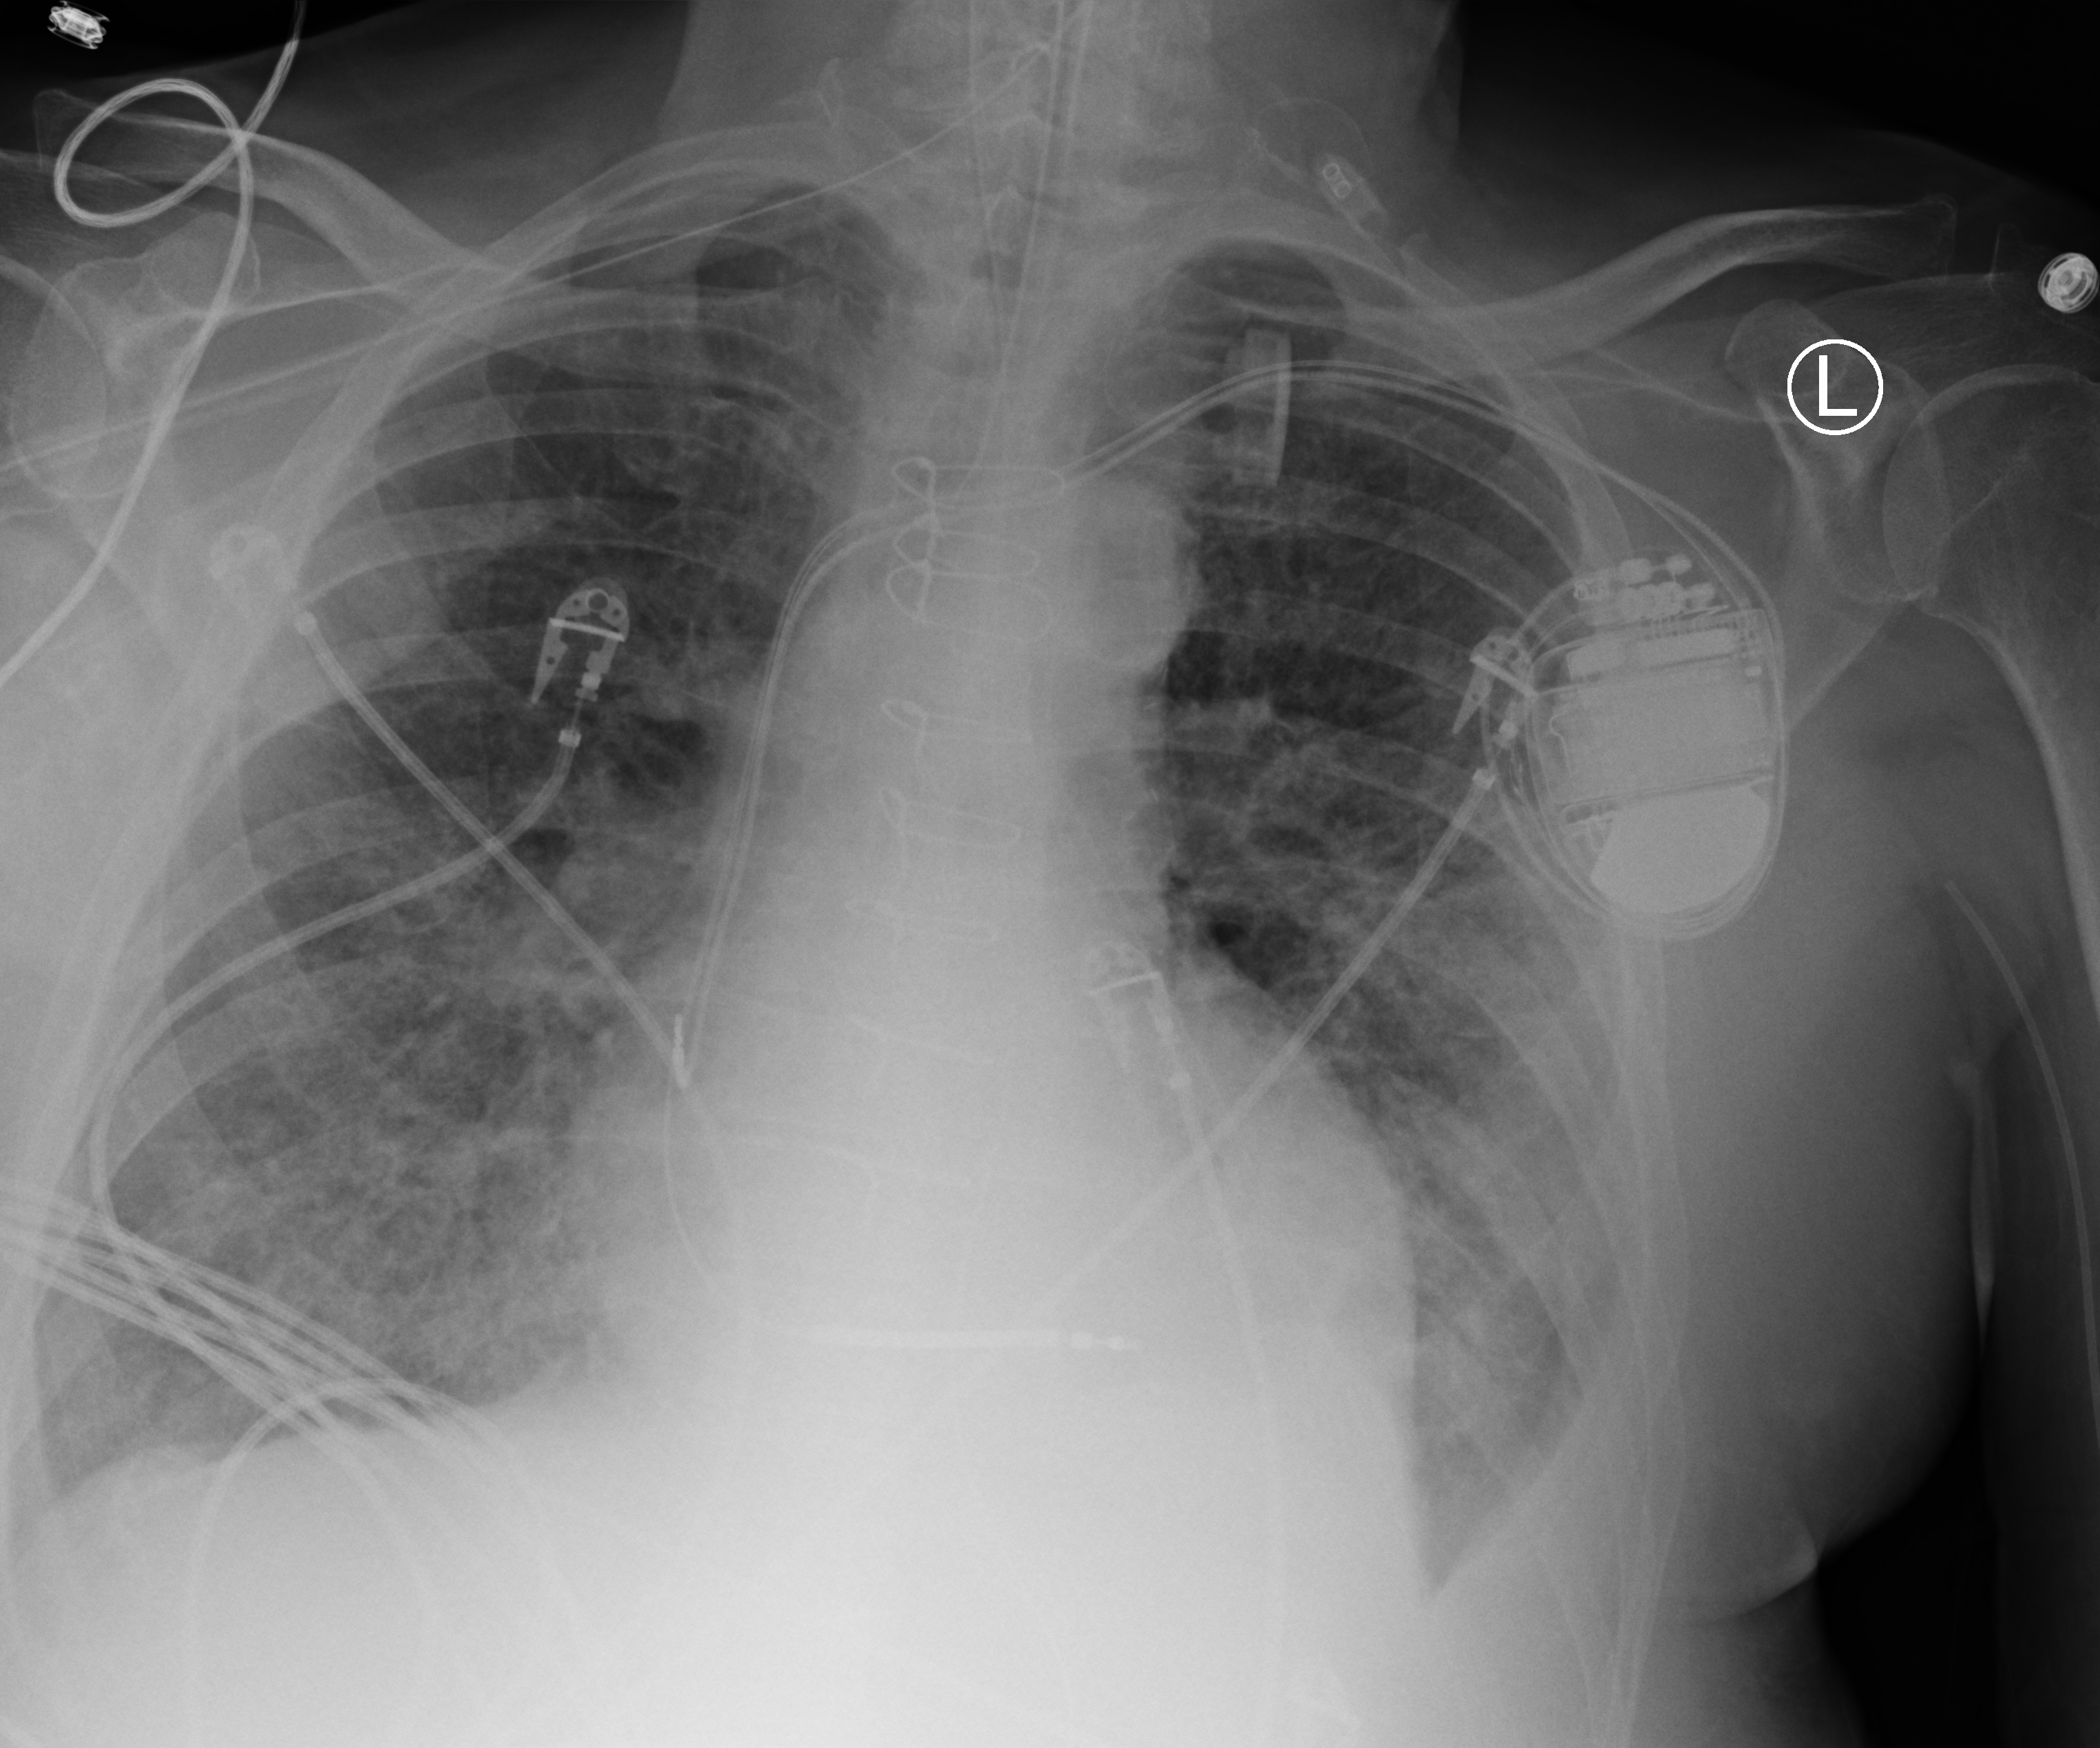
Frontal chest radiograph.
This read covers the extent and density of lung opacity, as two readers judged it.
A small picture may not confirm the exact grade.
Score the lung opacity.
Right lung: one reader saw ground-glass opacity, involving 51–75%; the other saw mixed opacity, mostly ground-glass, involving over 75%. Left lung: one reader saw ground-glass opacity, involving 51–75%; the other saw mixed opacity, mostly ground-glass, involving over 75%.